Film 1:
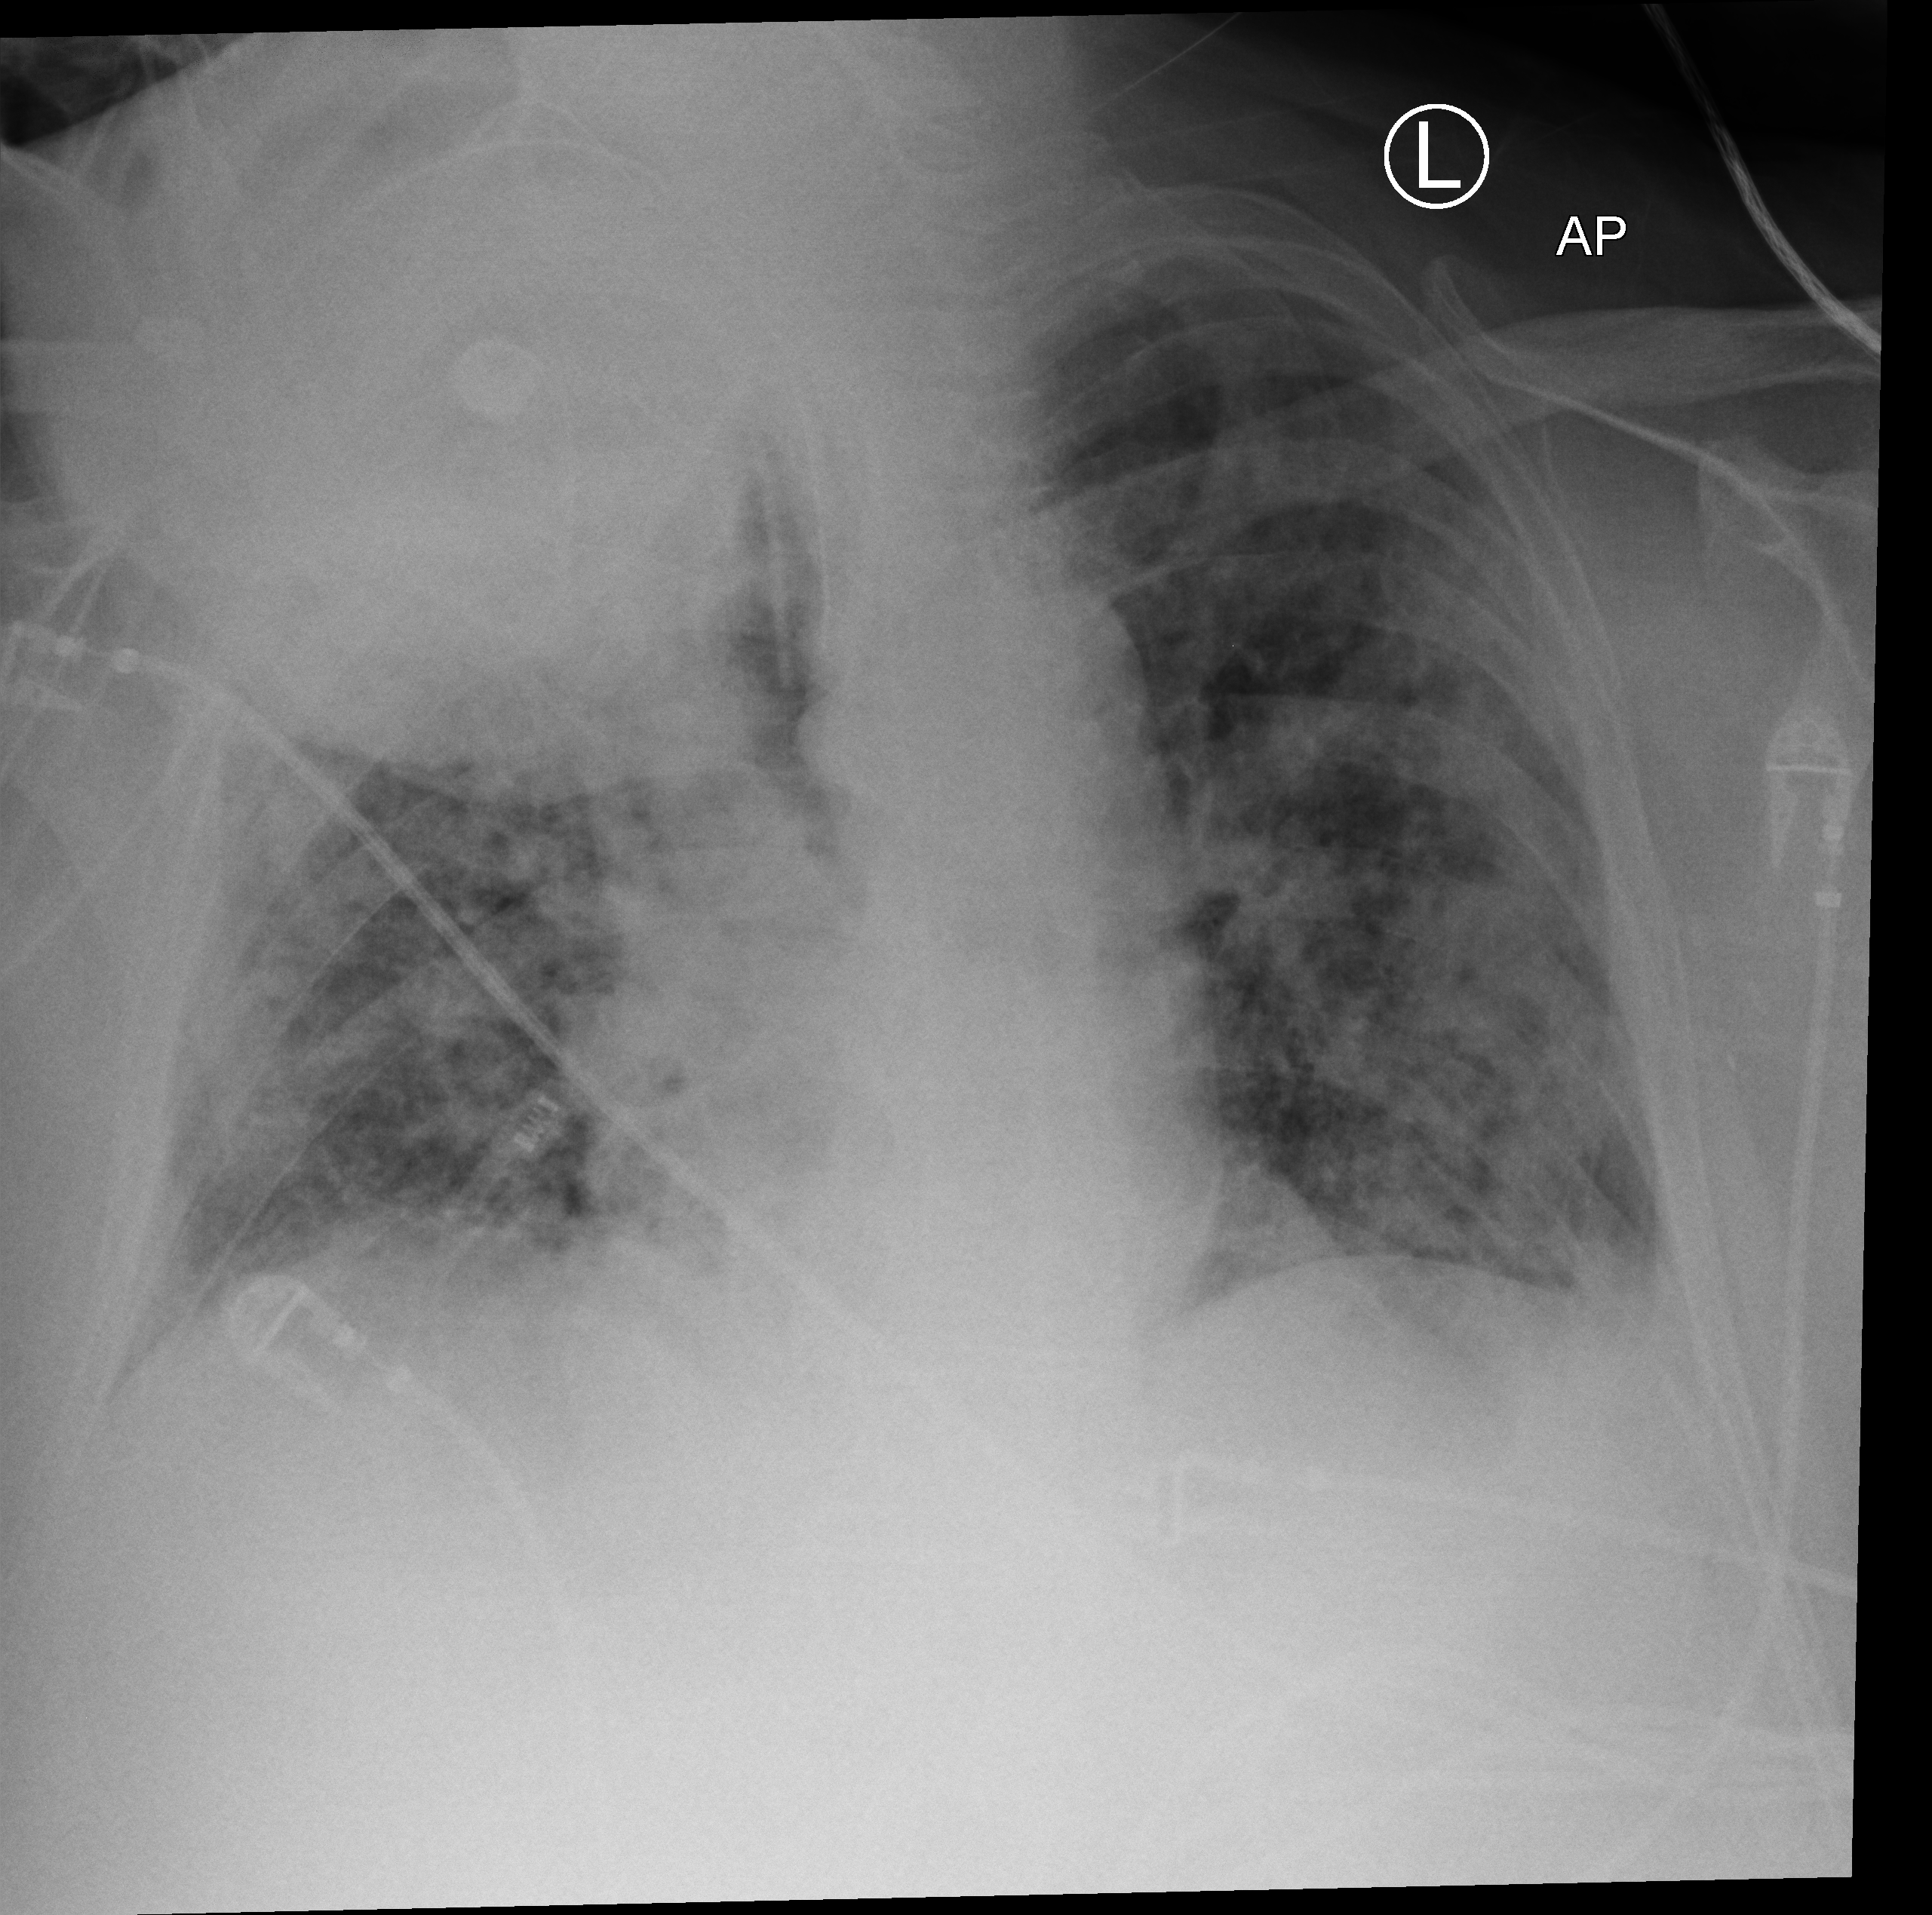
Frontal chest radiograph.
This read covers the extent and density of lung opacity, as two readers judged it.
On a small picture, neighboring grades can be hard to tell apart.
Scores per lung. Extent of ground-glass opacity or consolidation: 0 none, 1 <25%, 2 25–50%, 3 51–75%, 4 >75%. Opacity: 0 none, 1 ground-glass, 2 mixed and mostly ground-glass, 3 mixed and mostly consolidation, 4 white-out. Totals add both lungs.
Reader 1: extent right 4, left 4 (total 8); opacity right 2, left 2 (total 4).
Reader 2: extent right 4, left 4 (total 8); opacity right 2, left 2 (total 4).
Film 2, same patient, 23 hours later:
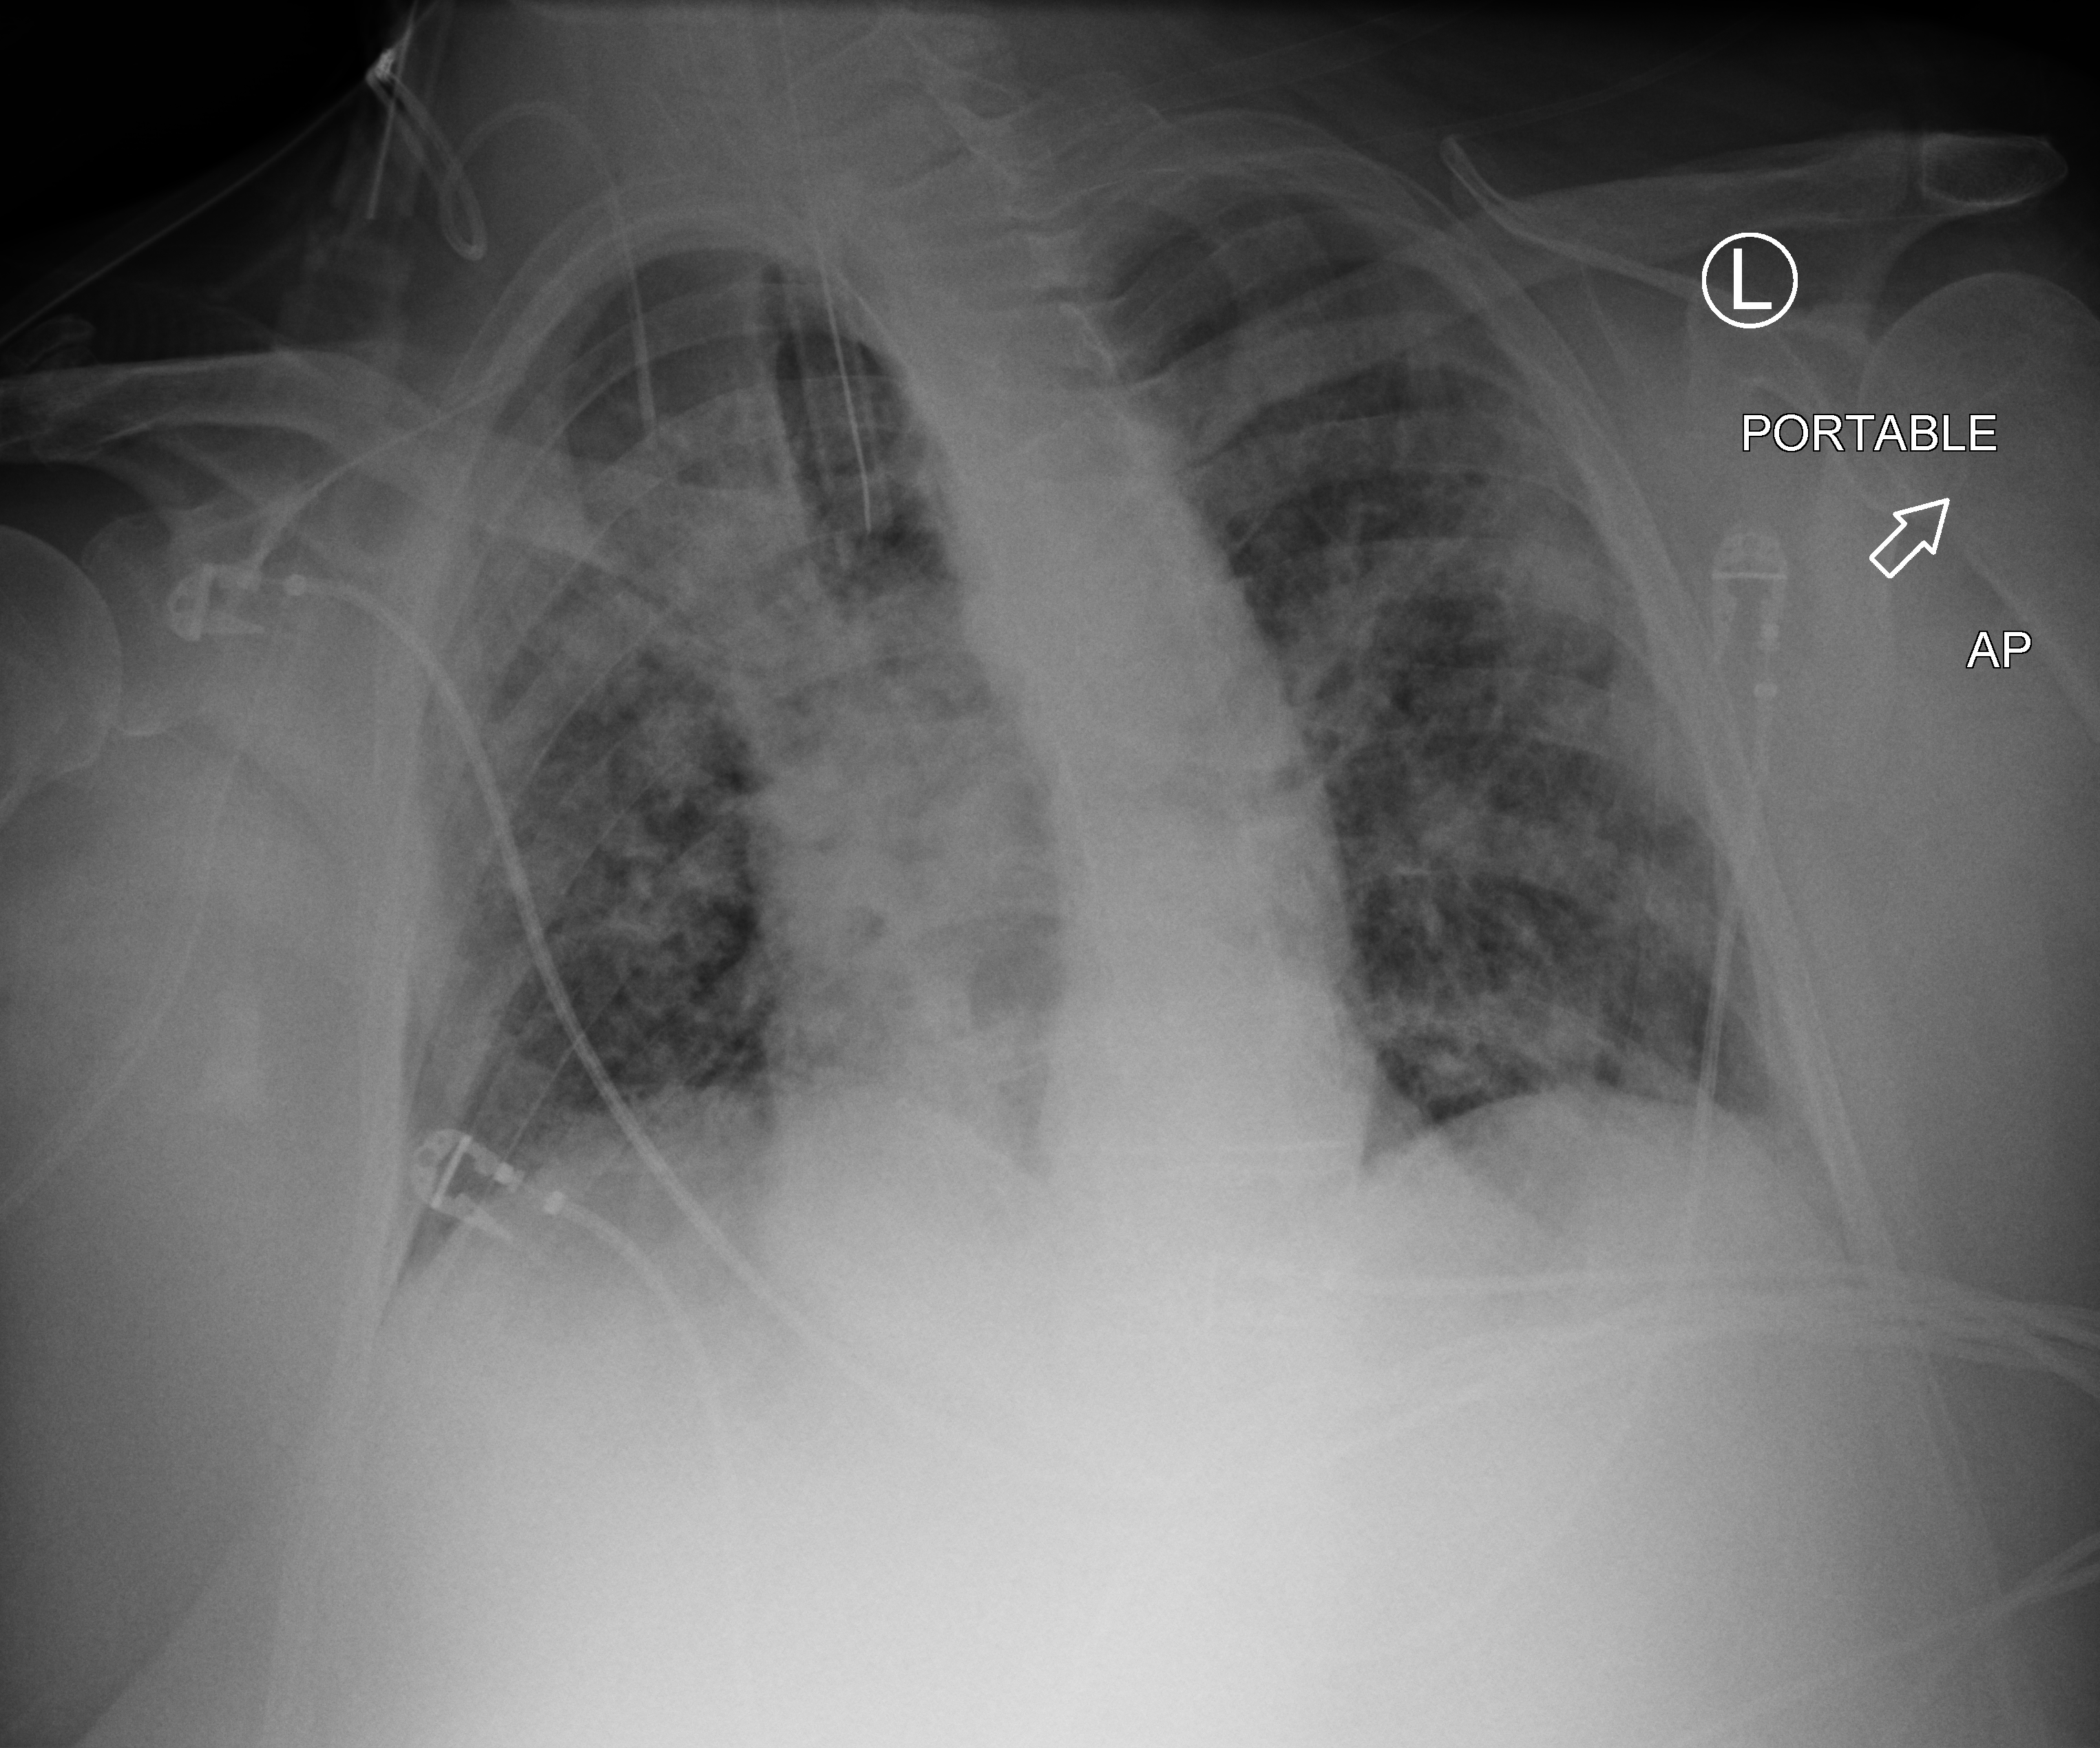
Reader 1: extent right 4, left 4 (total 8); opacity right 2, left 2 (total 4).
Reader 2: extent right 4, left 4 (total 8); opacity right 2, left 2 (total 4).
The first and last films have the same mean total extent, 8 of 8.